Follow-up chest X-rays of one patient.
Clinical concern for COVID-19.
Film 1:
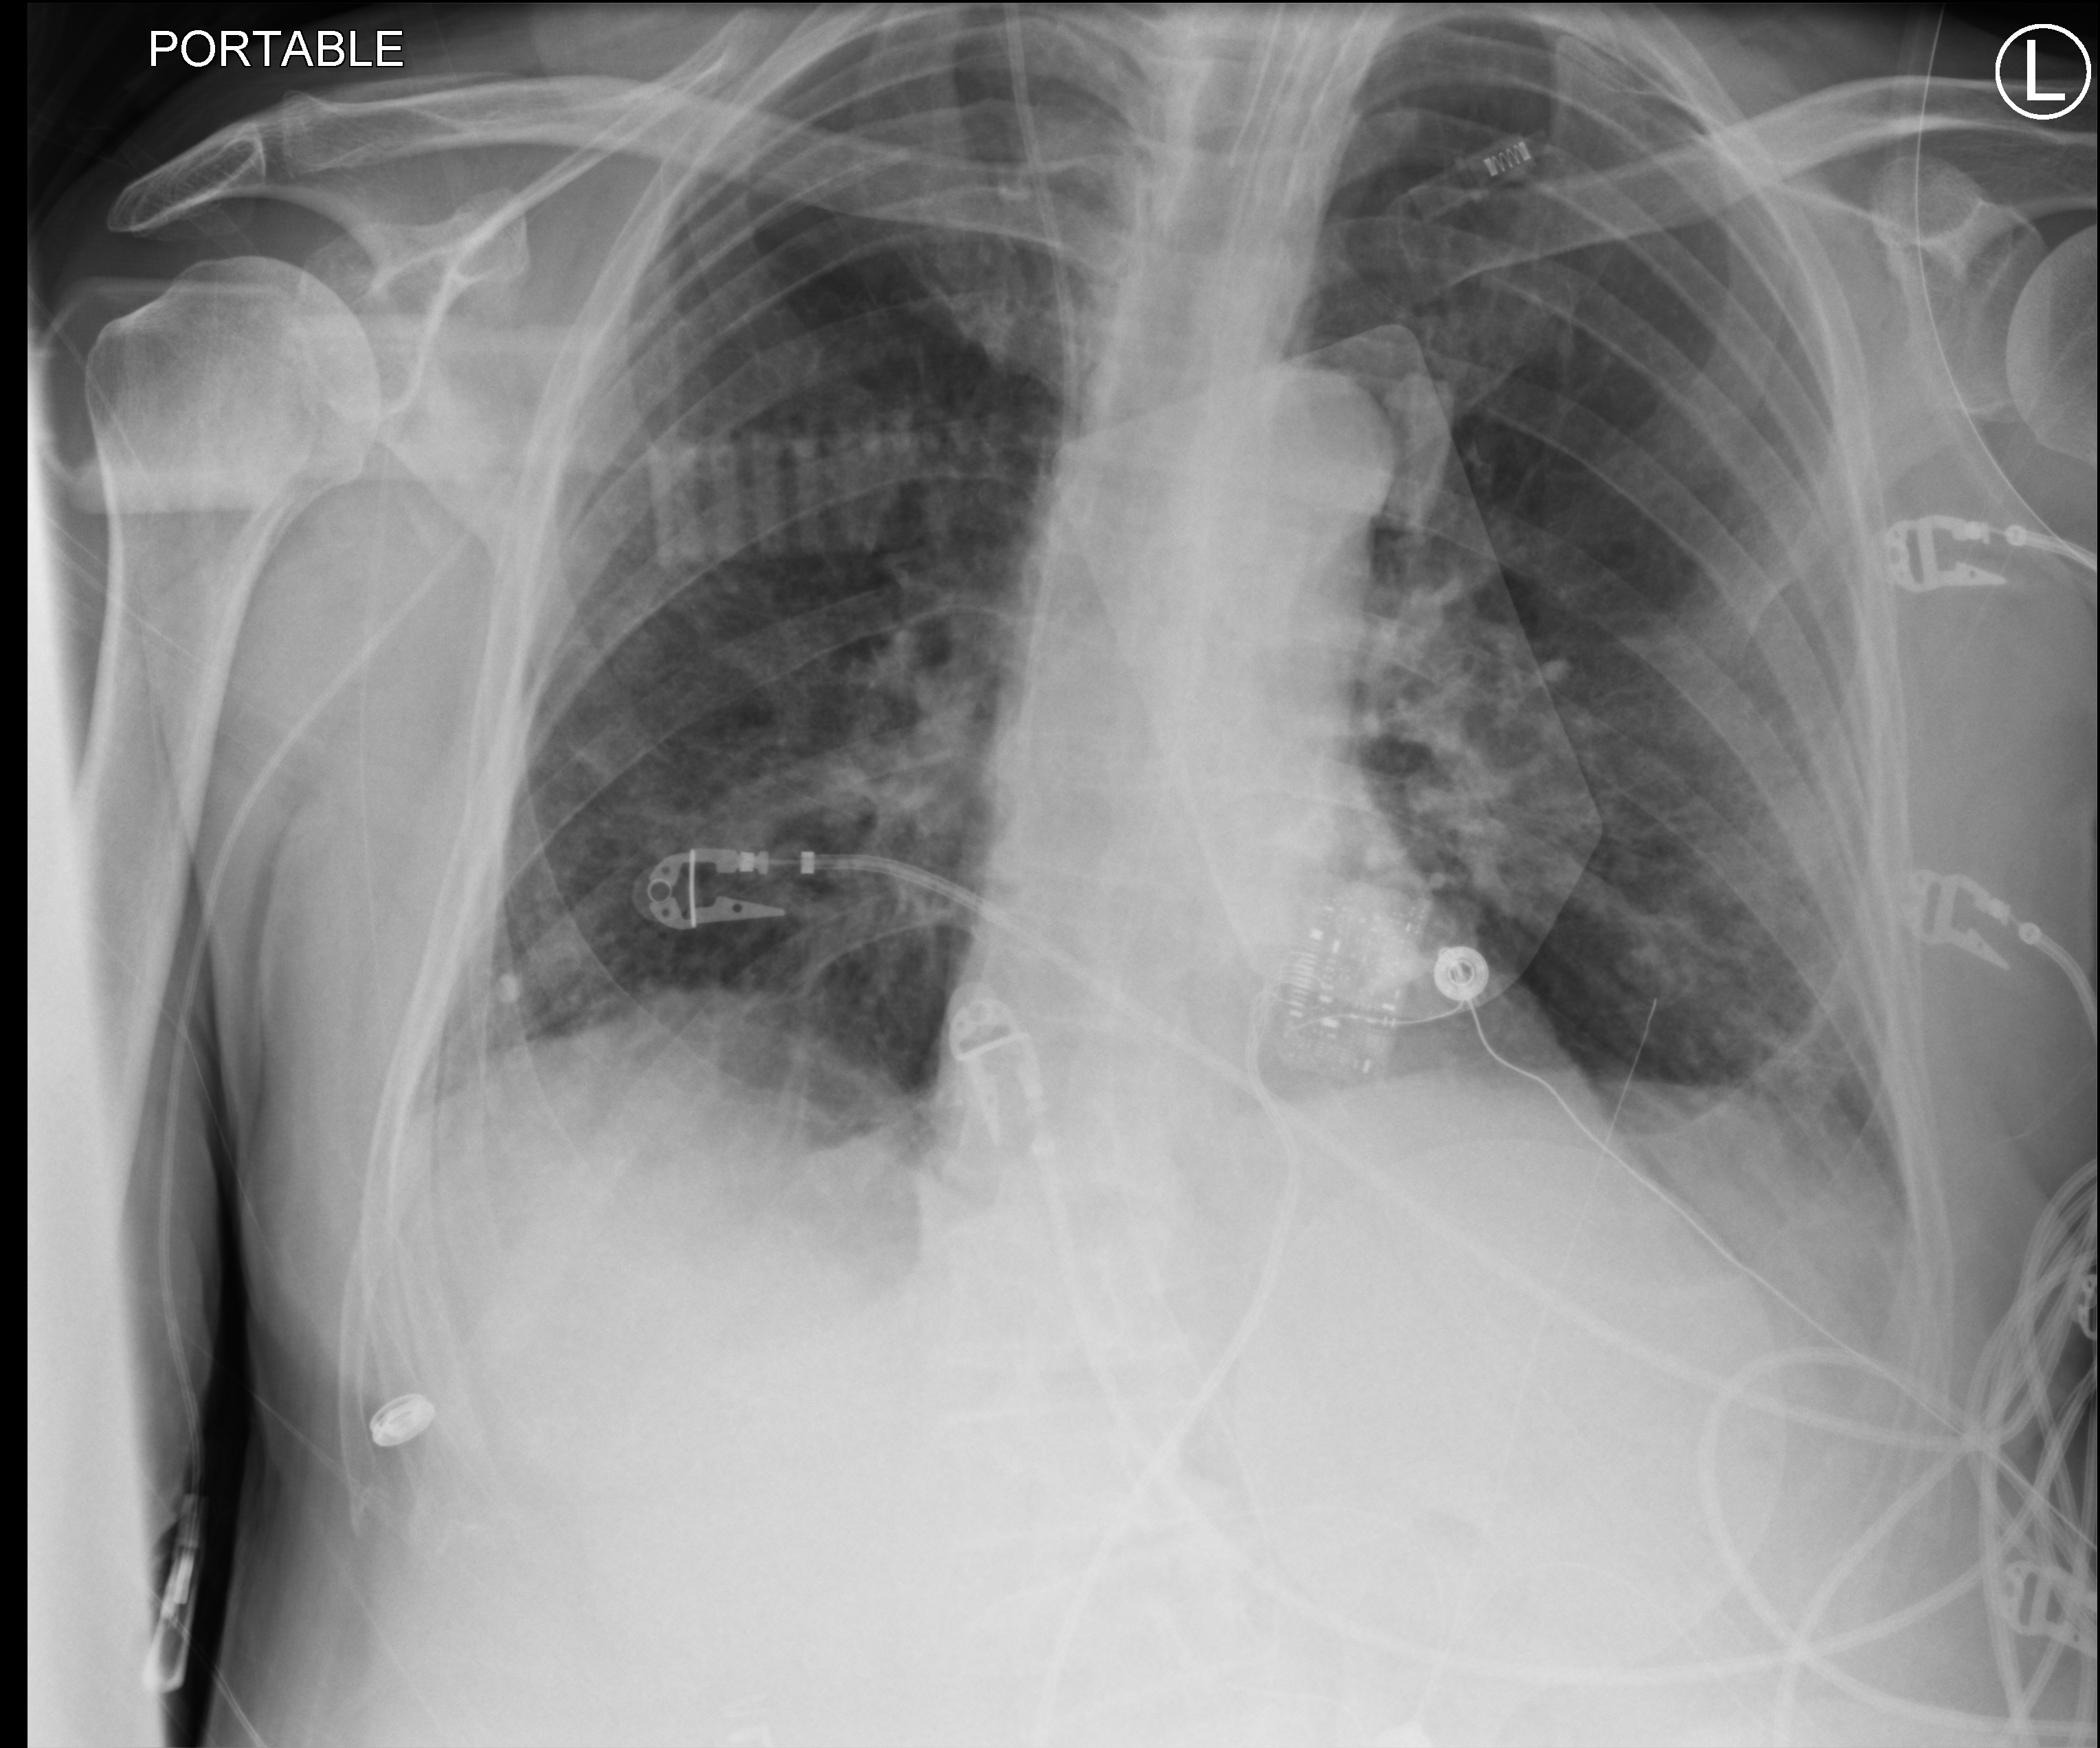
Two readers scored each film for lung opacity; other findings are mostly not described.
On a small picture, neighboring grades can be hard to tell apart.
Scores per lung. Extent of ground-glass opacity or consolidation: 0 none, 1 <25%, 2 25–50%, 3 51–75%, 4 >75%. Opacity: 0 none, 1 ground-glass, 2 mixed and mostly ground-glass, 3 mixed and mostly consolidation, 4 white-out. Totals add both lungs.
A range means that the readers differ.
Right lung extent 1–2, opacity 1; left lung extent 2, opacity 1. Mean totals: extent 3.5 of 8, opacity 2 of 8.
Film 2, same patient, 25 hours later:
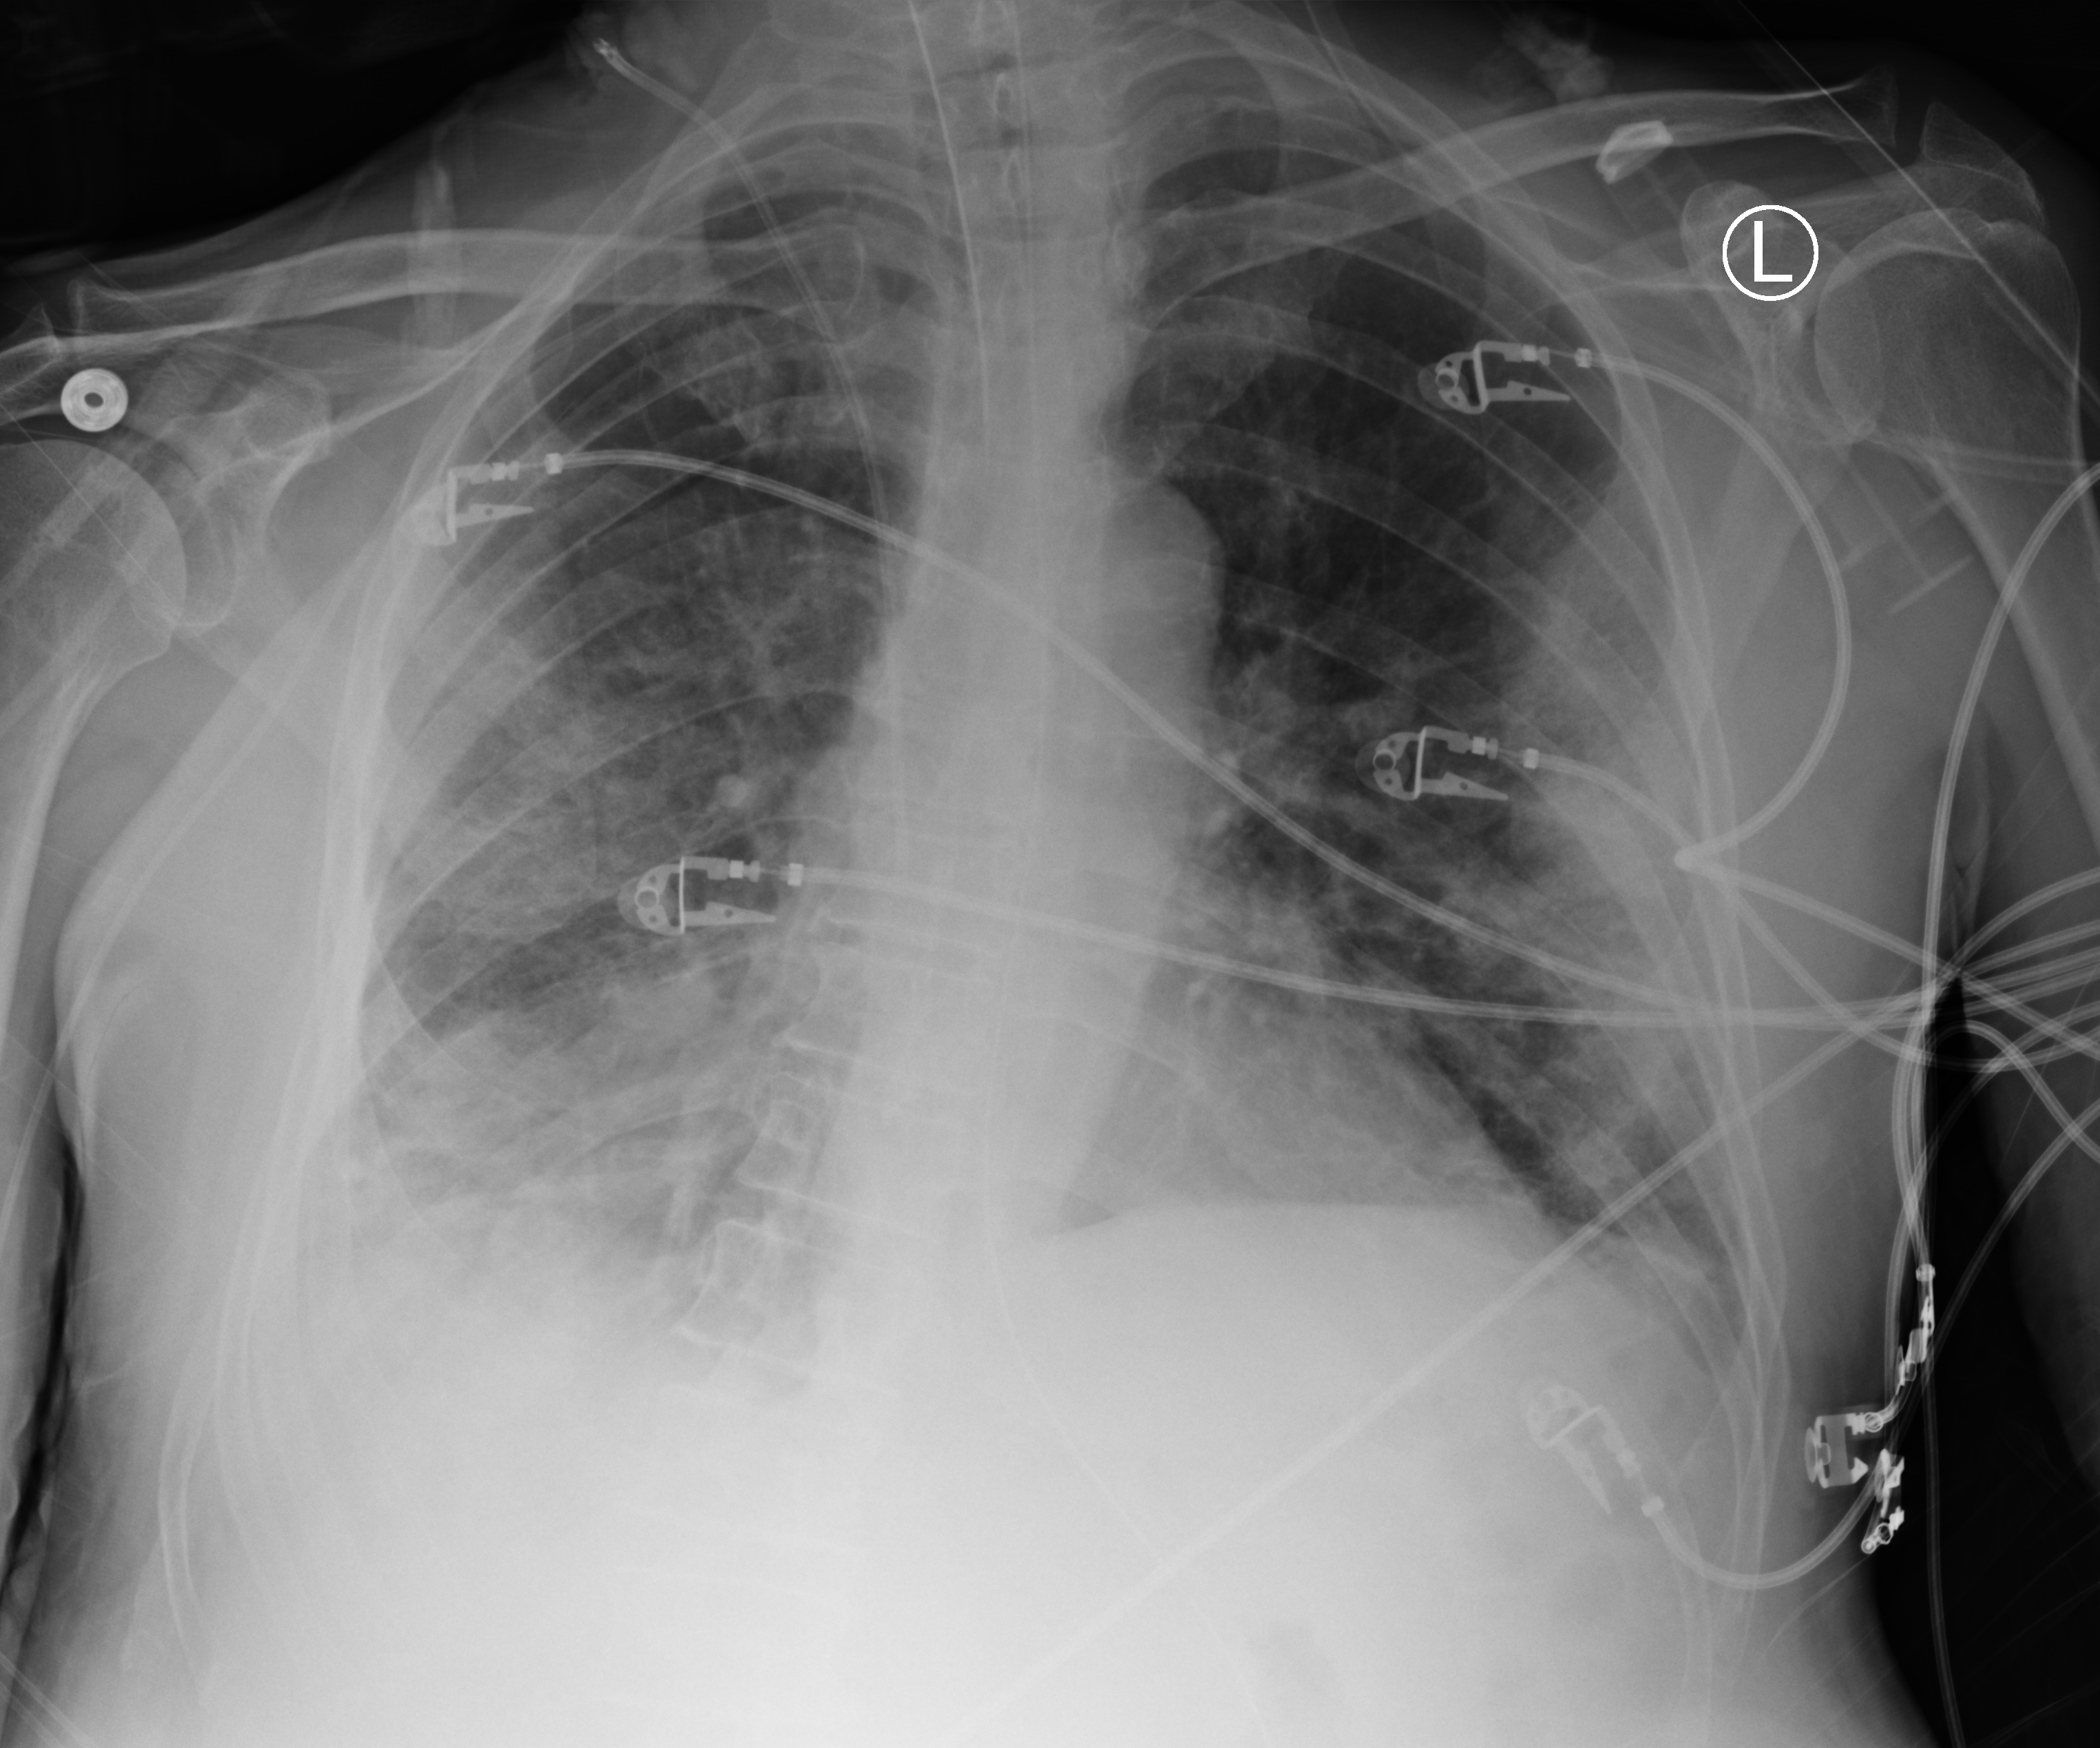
Right lung extent 3, opacity 2; left lung extent 3, opacity 2. Mean totals: extent 6 of 8, opacity 4 of 8.
From the first film to the last, mean total extent rose from 3.5 to 6 of 8.